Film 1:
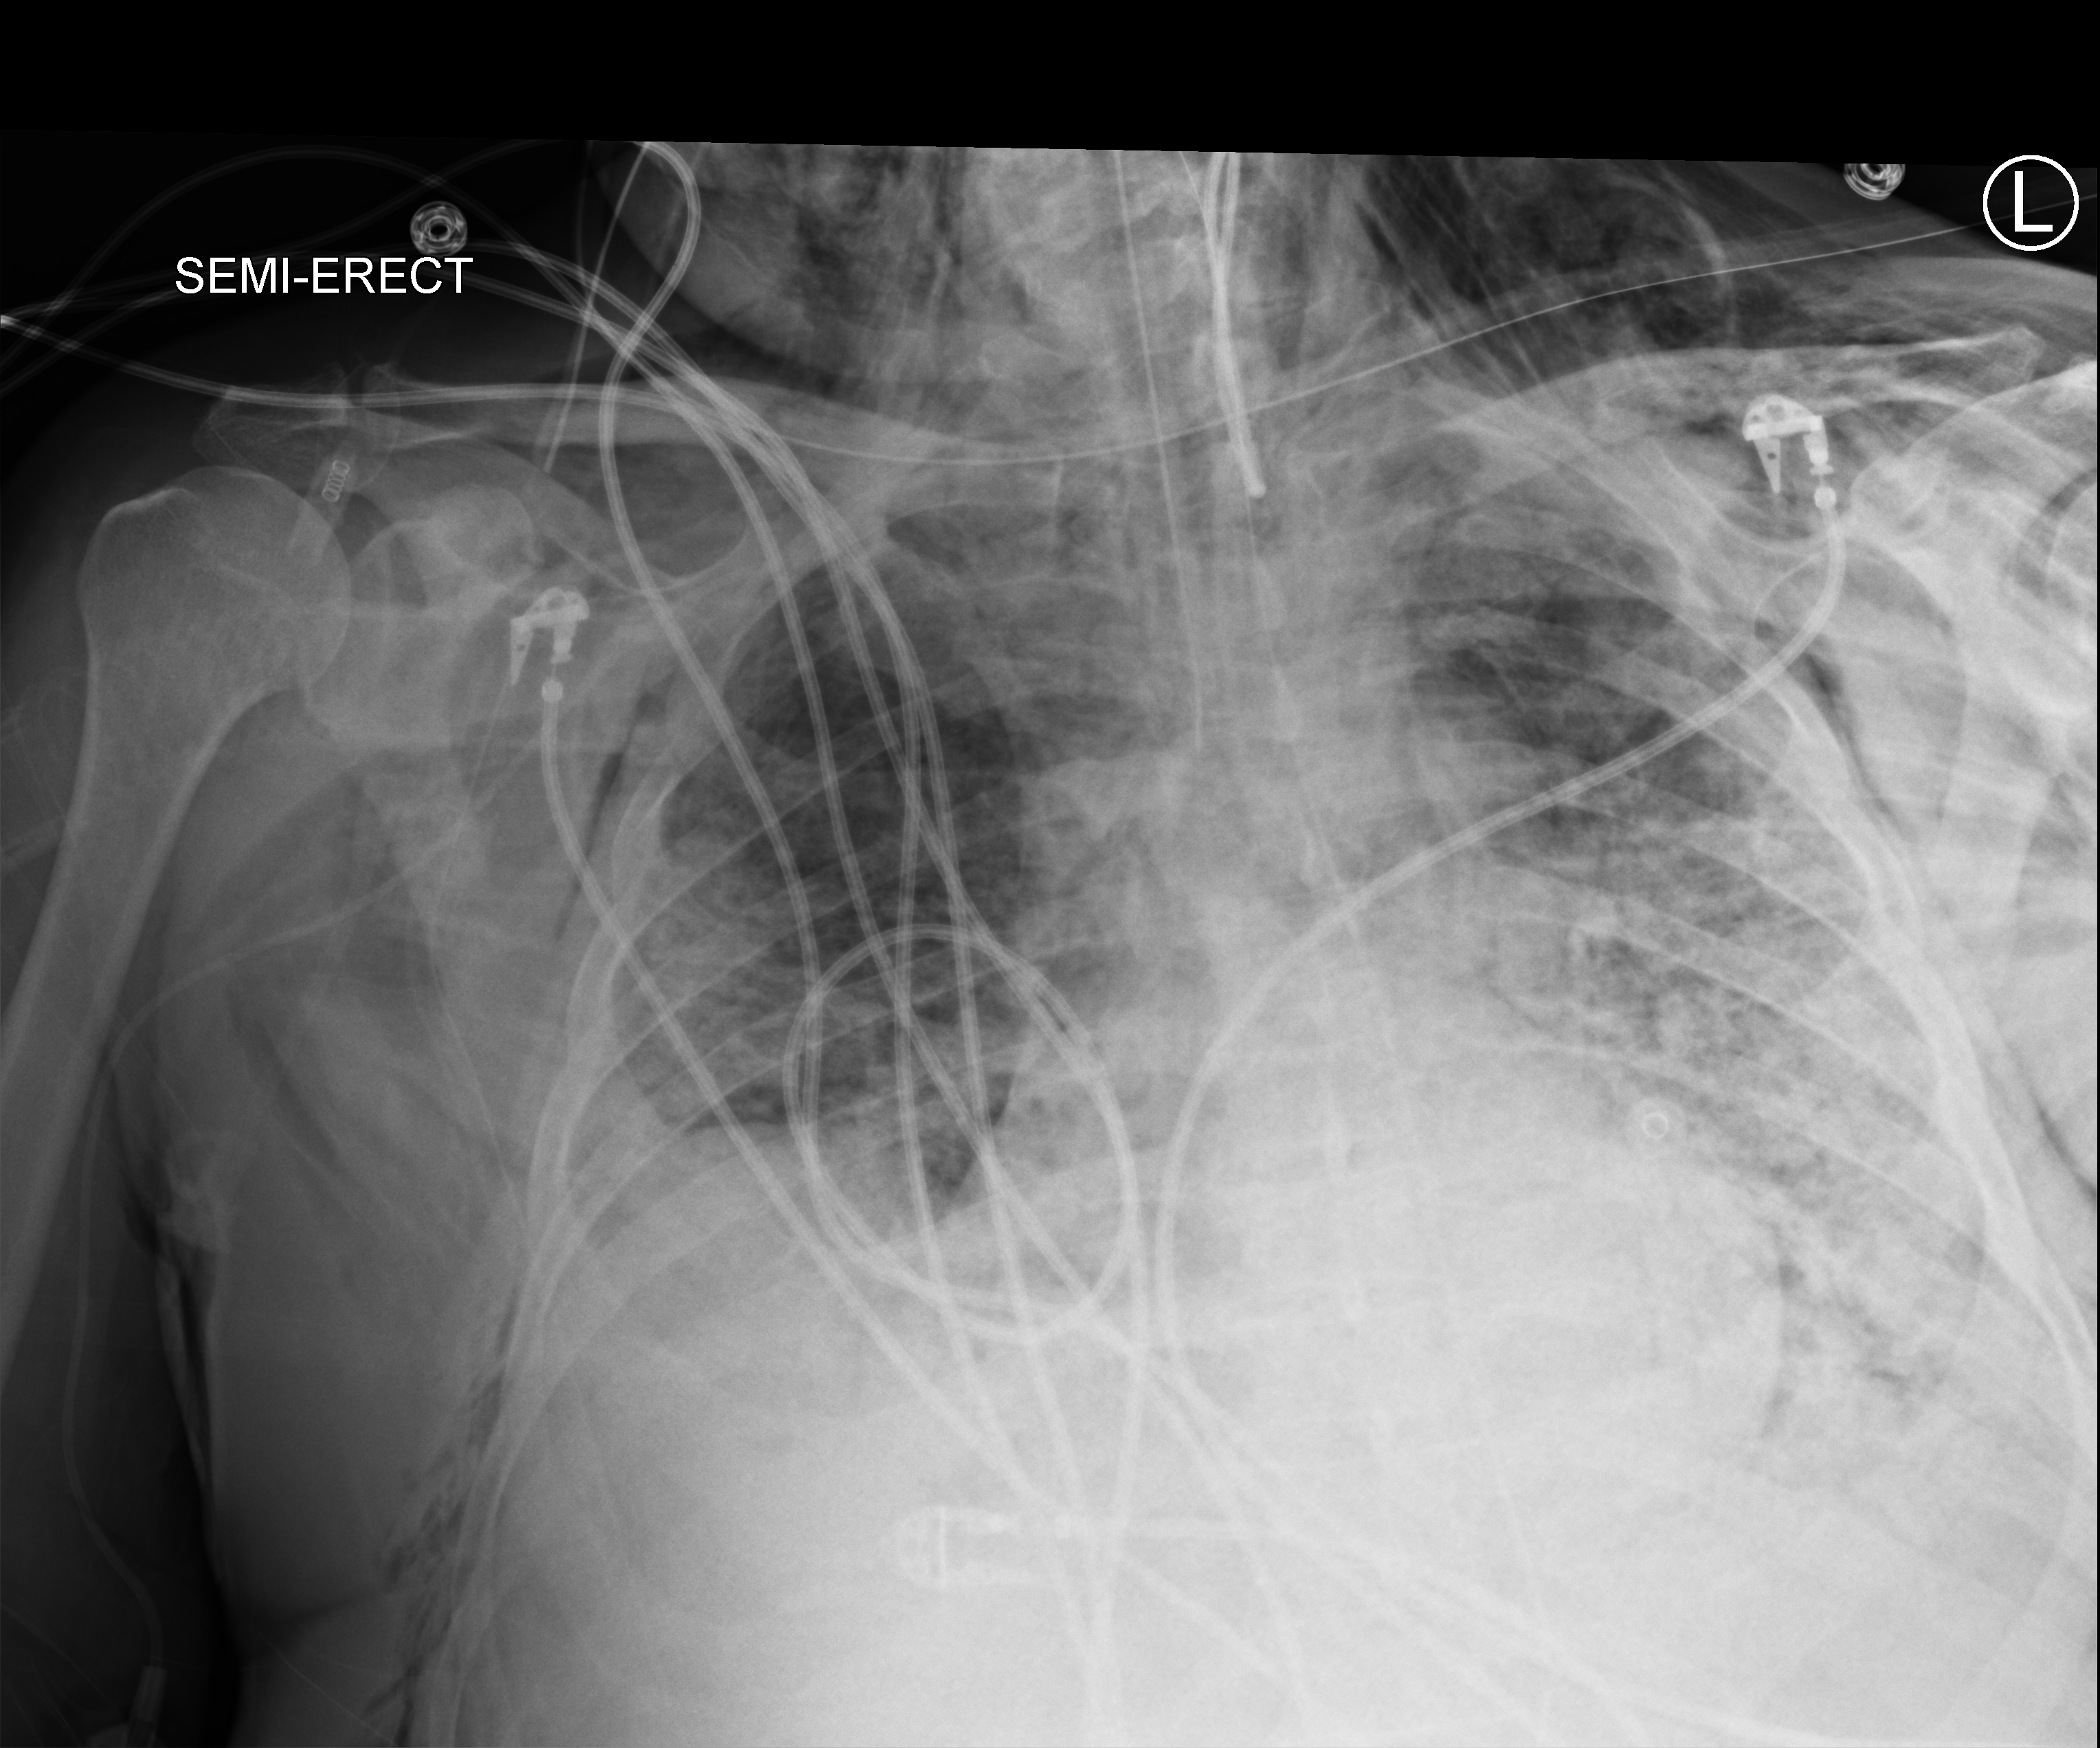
Frontal chest film.
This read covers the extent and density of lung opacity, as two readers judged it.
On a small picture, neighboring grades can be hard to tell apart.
Right lung: one reader saw mixed opacity, mostly ground-glass, involving 25–50%; the other saw mixed opacity, mostly consolidation, involving 51–75%. Left lung: mixed opacity, mostly consolidation, involving 51–100% (readers differ).
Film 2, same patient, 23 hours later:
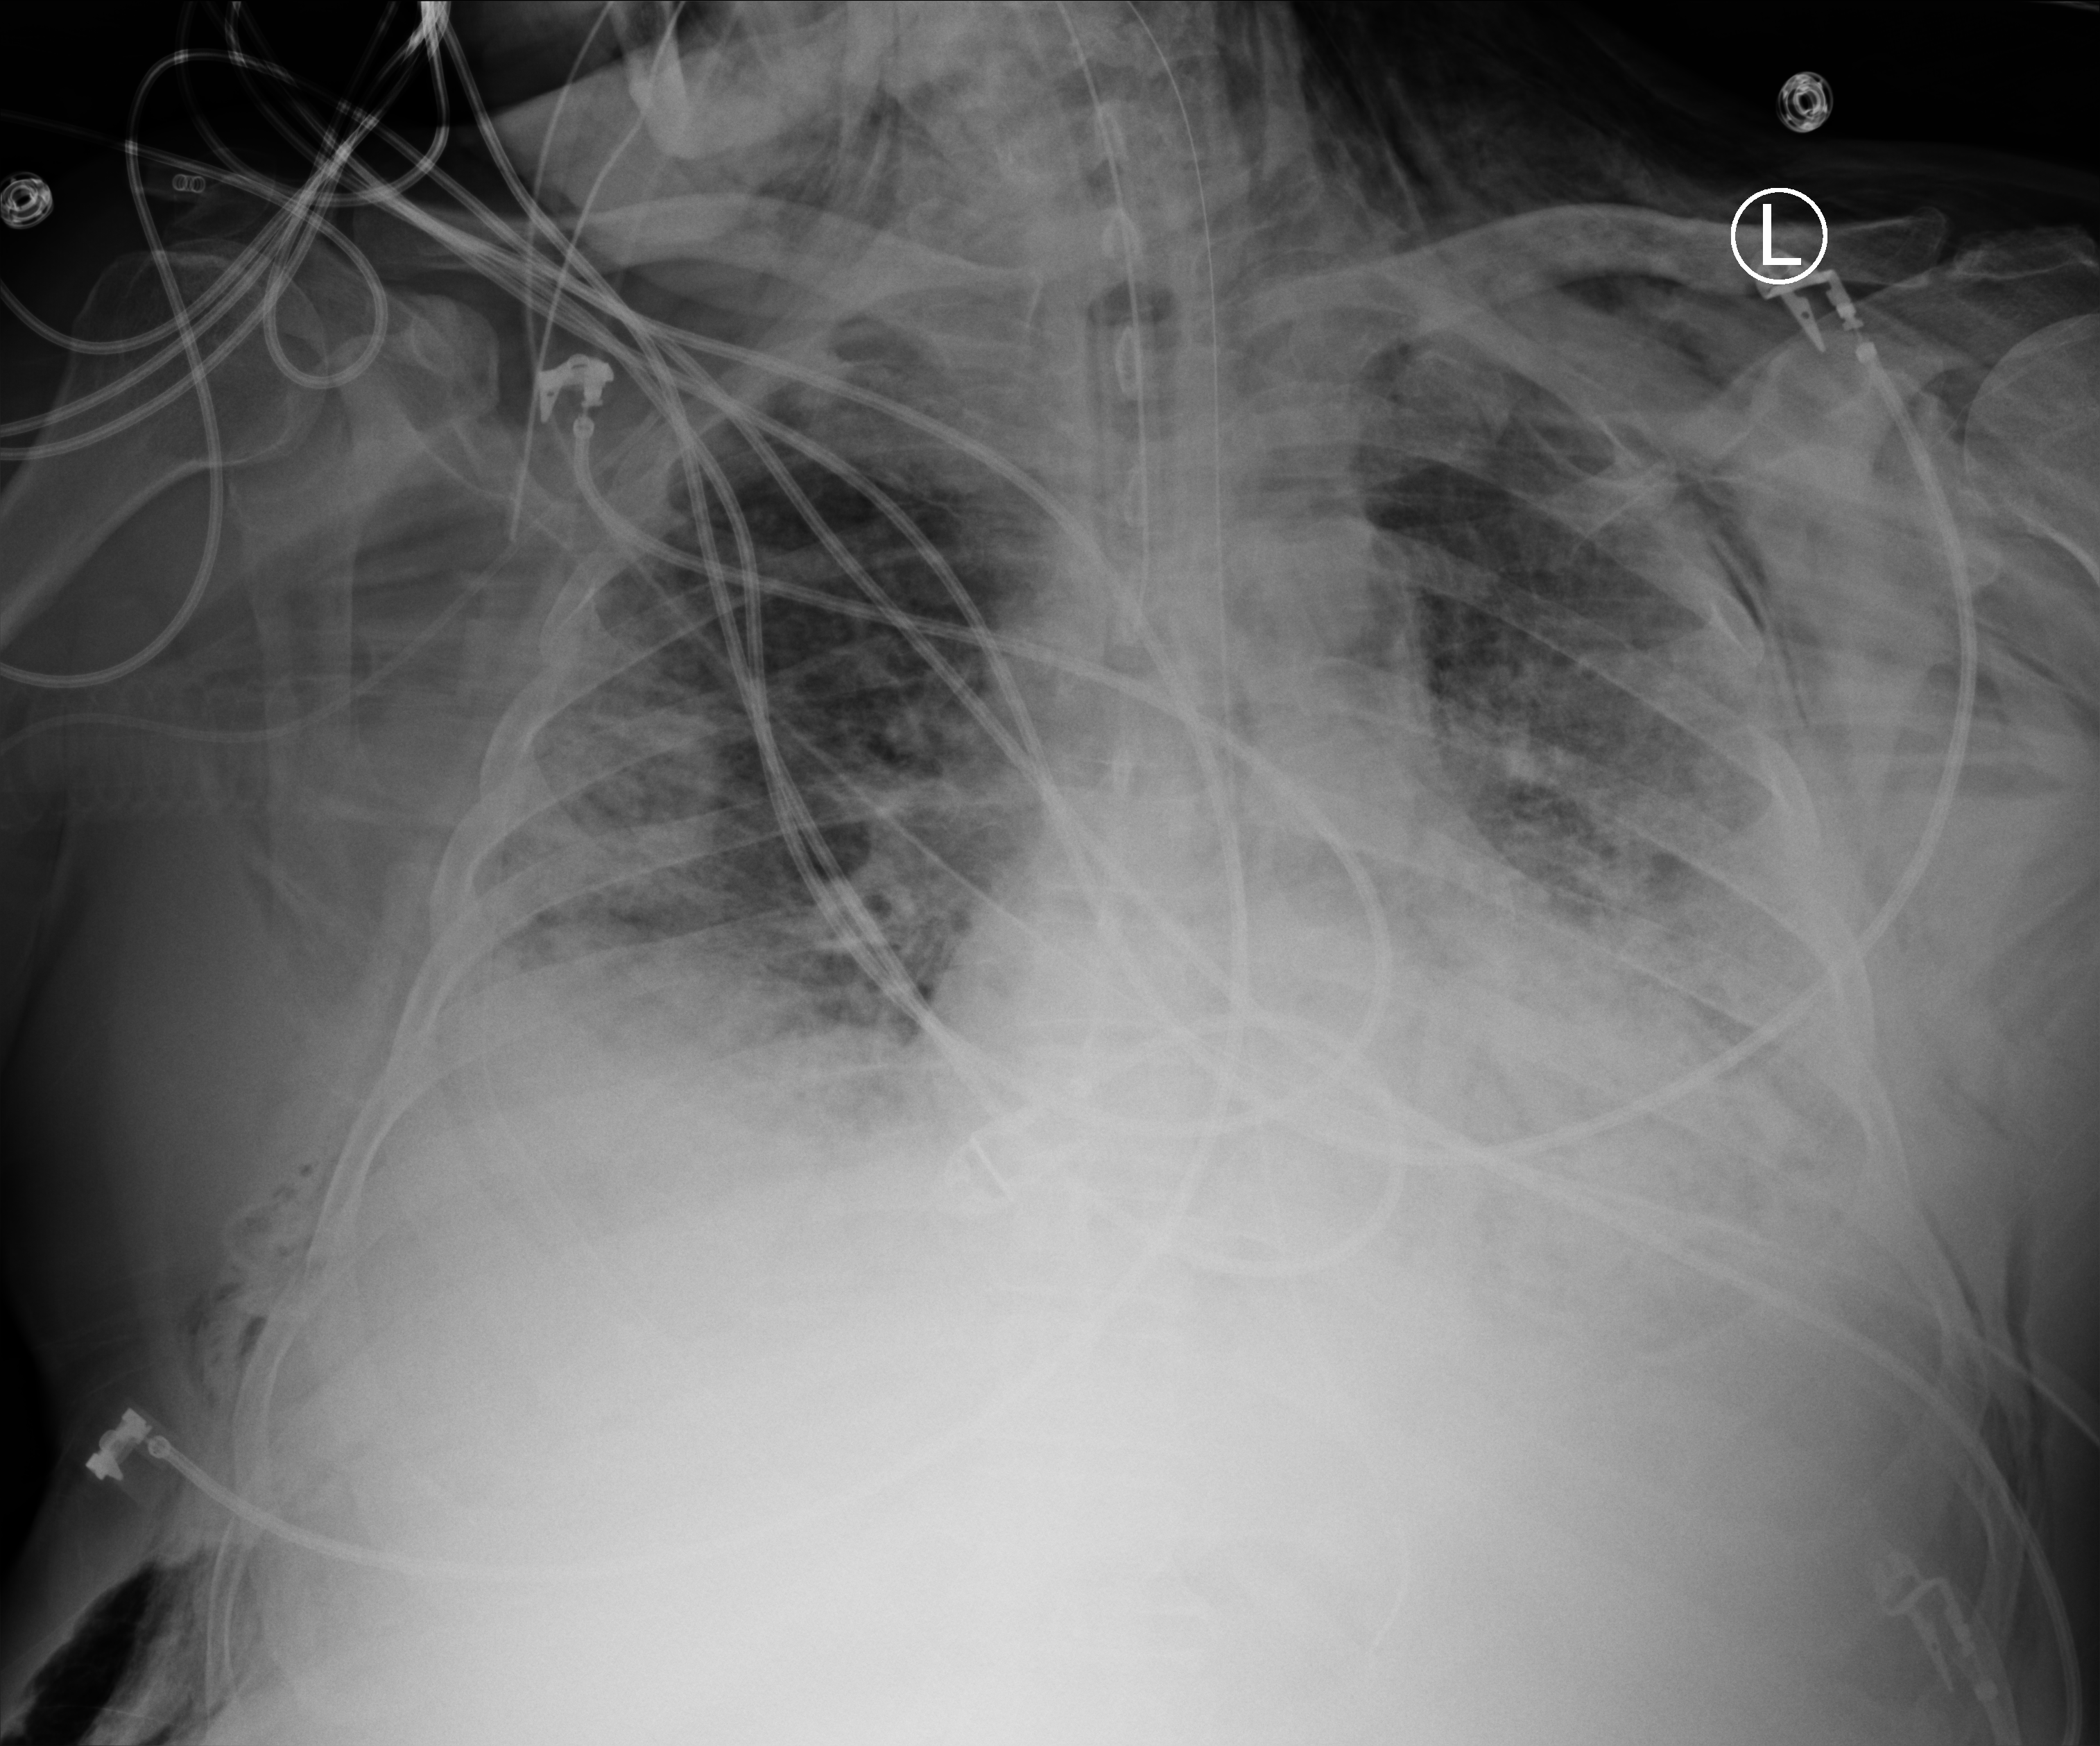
Right lung: one reader saw mixed opacity, mostly ground-glass, involving 25–50%; the other saw mixed opacity, mostly consolidation, involving 51–75%. Left lung: mixed opacity, mostly consolidation, involving 51–75%.
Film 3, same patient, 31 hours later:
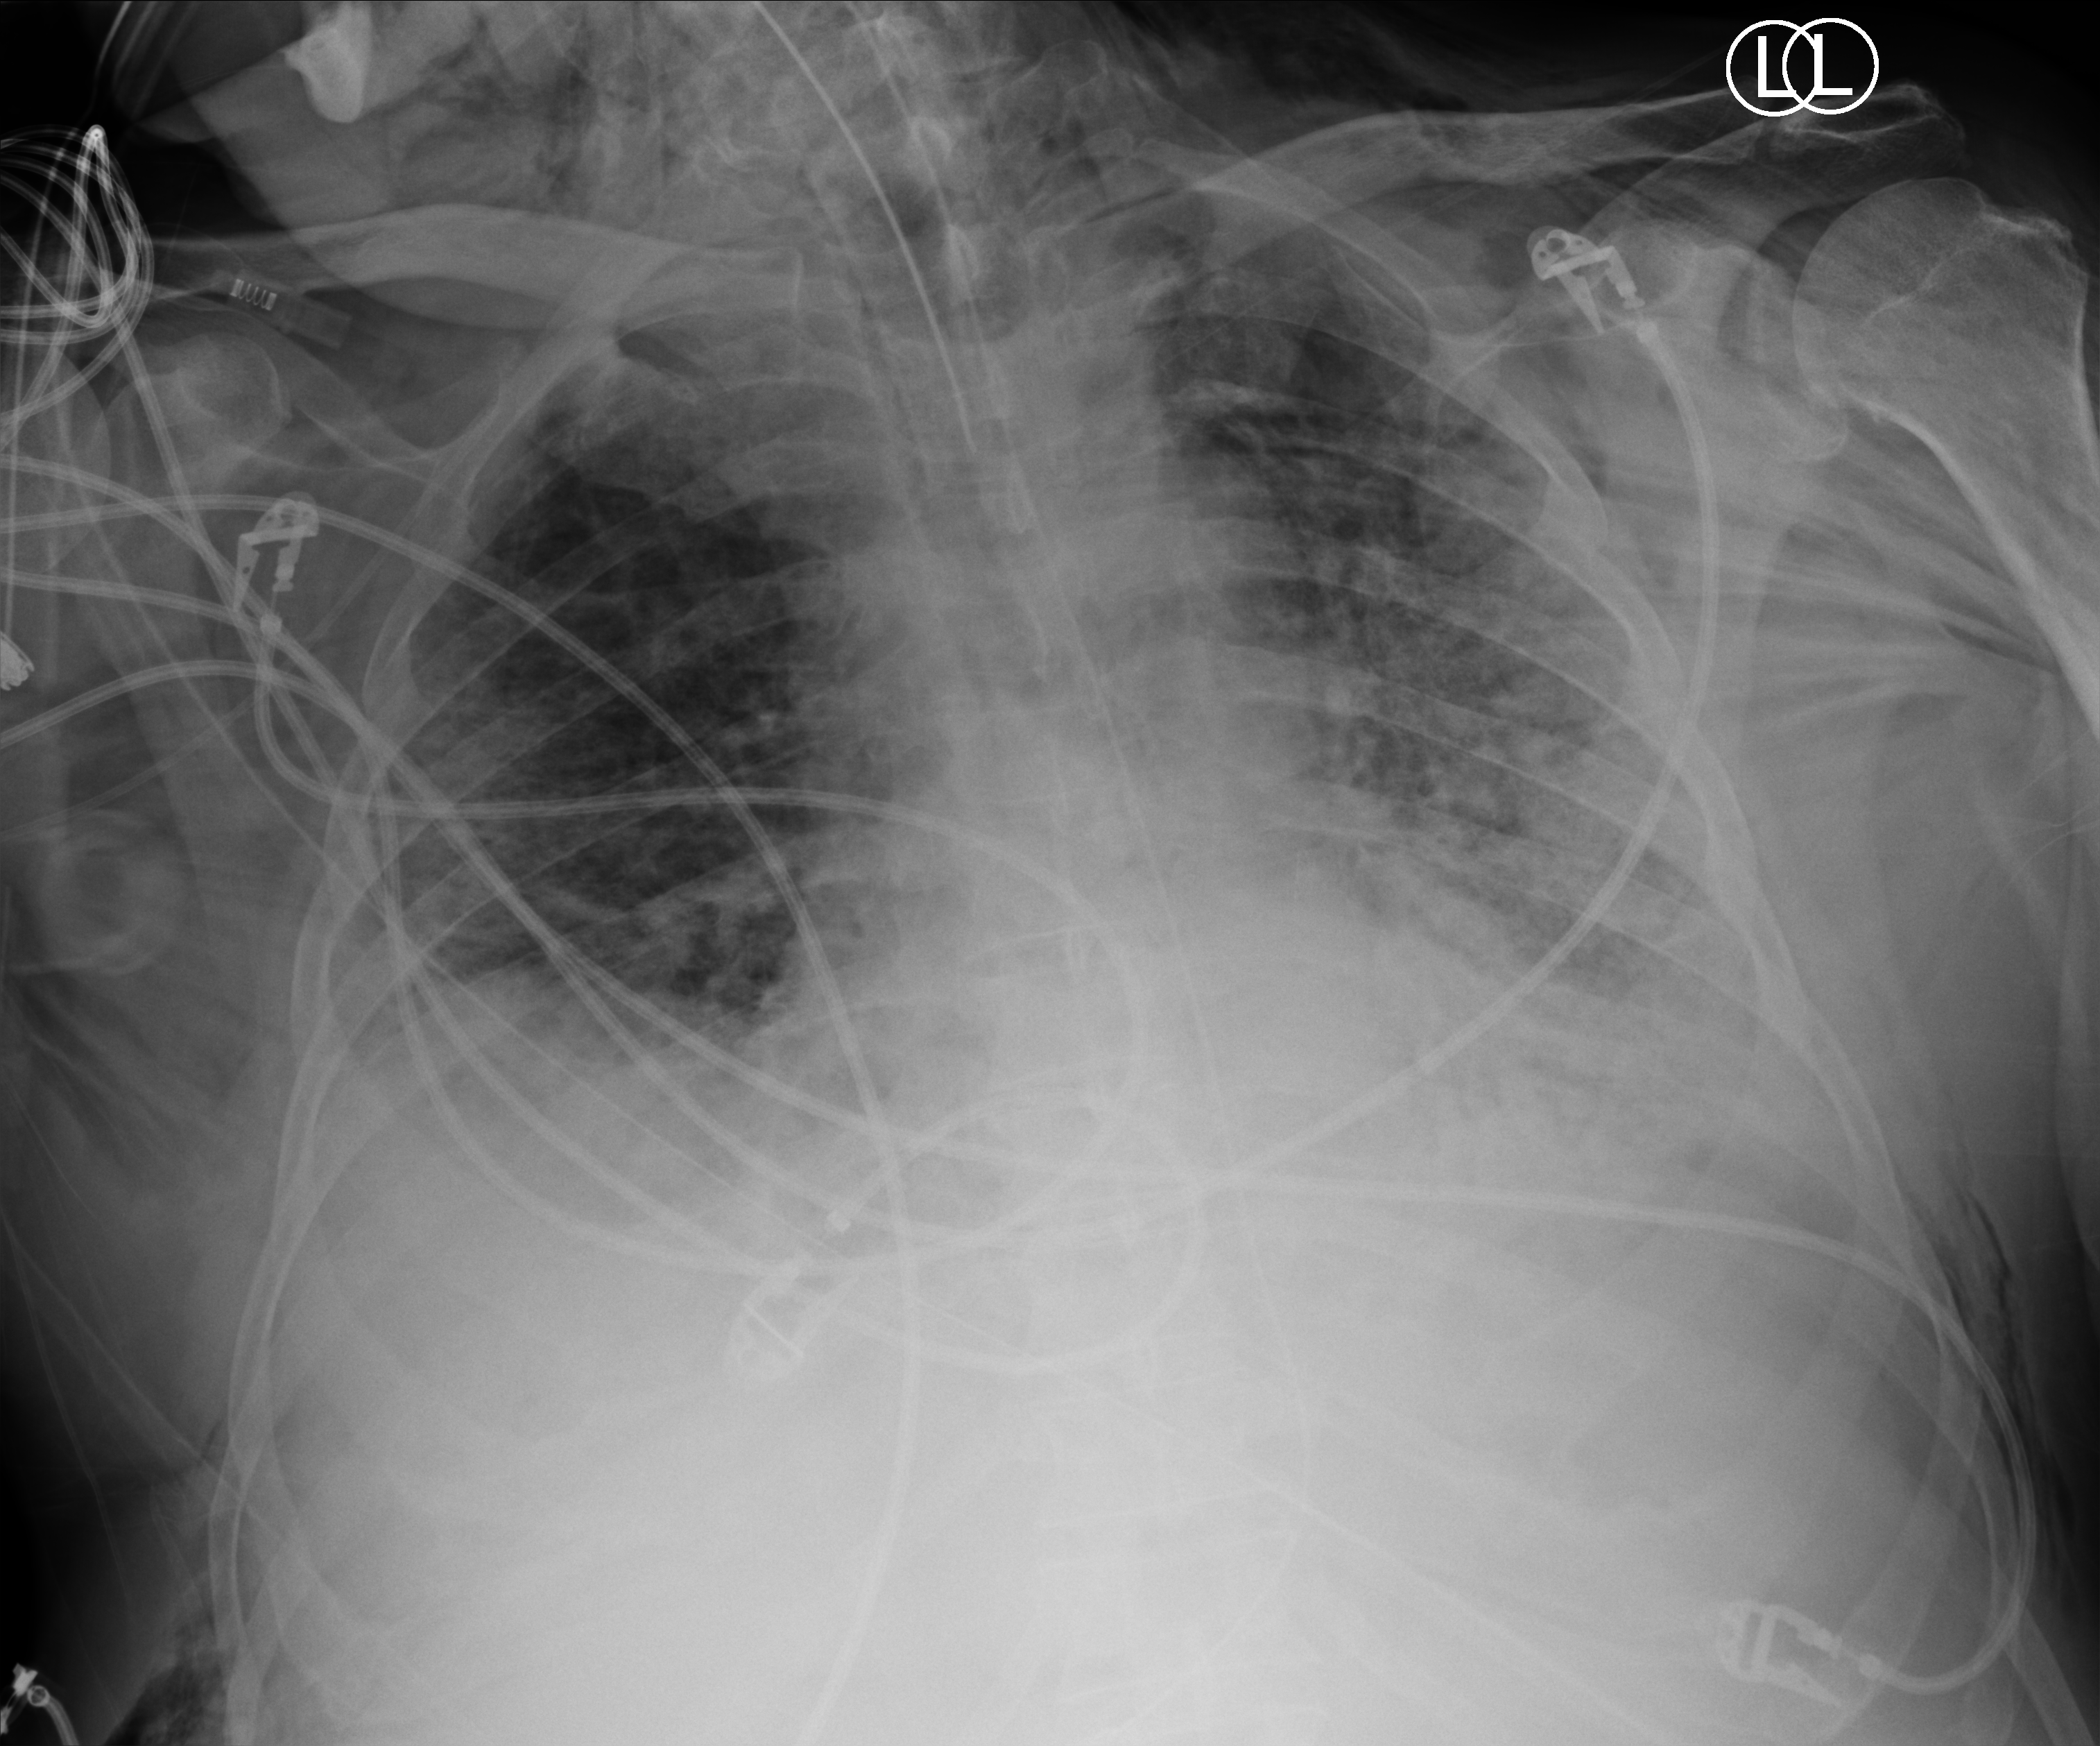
Right lung: one reader saw ground-glass opacity, involving 25–50%; the other saw mixed opacity, mostly consolidation, involving 25–50%. Left lung: mixed opacity, mostly consolidation, involving 51–75%.
Mean total extent fell from 6 of 8 on the first film to 5 on the last.